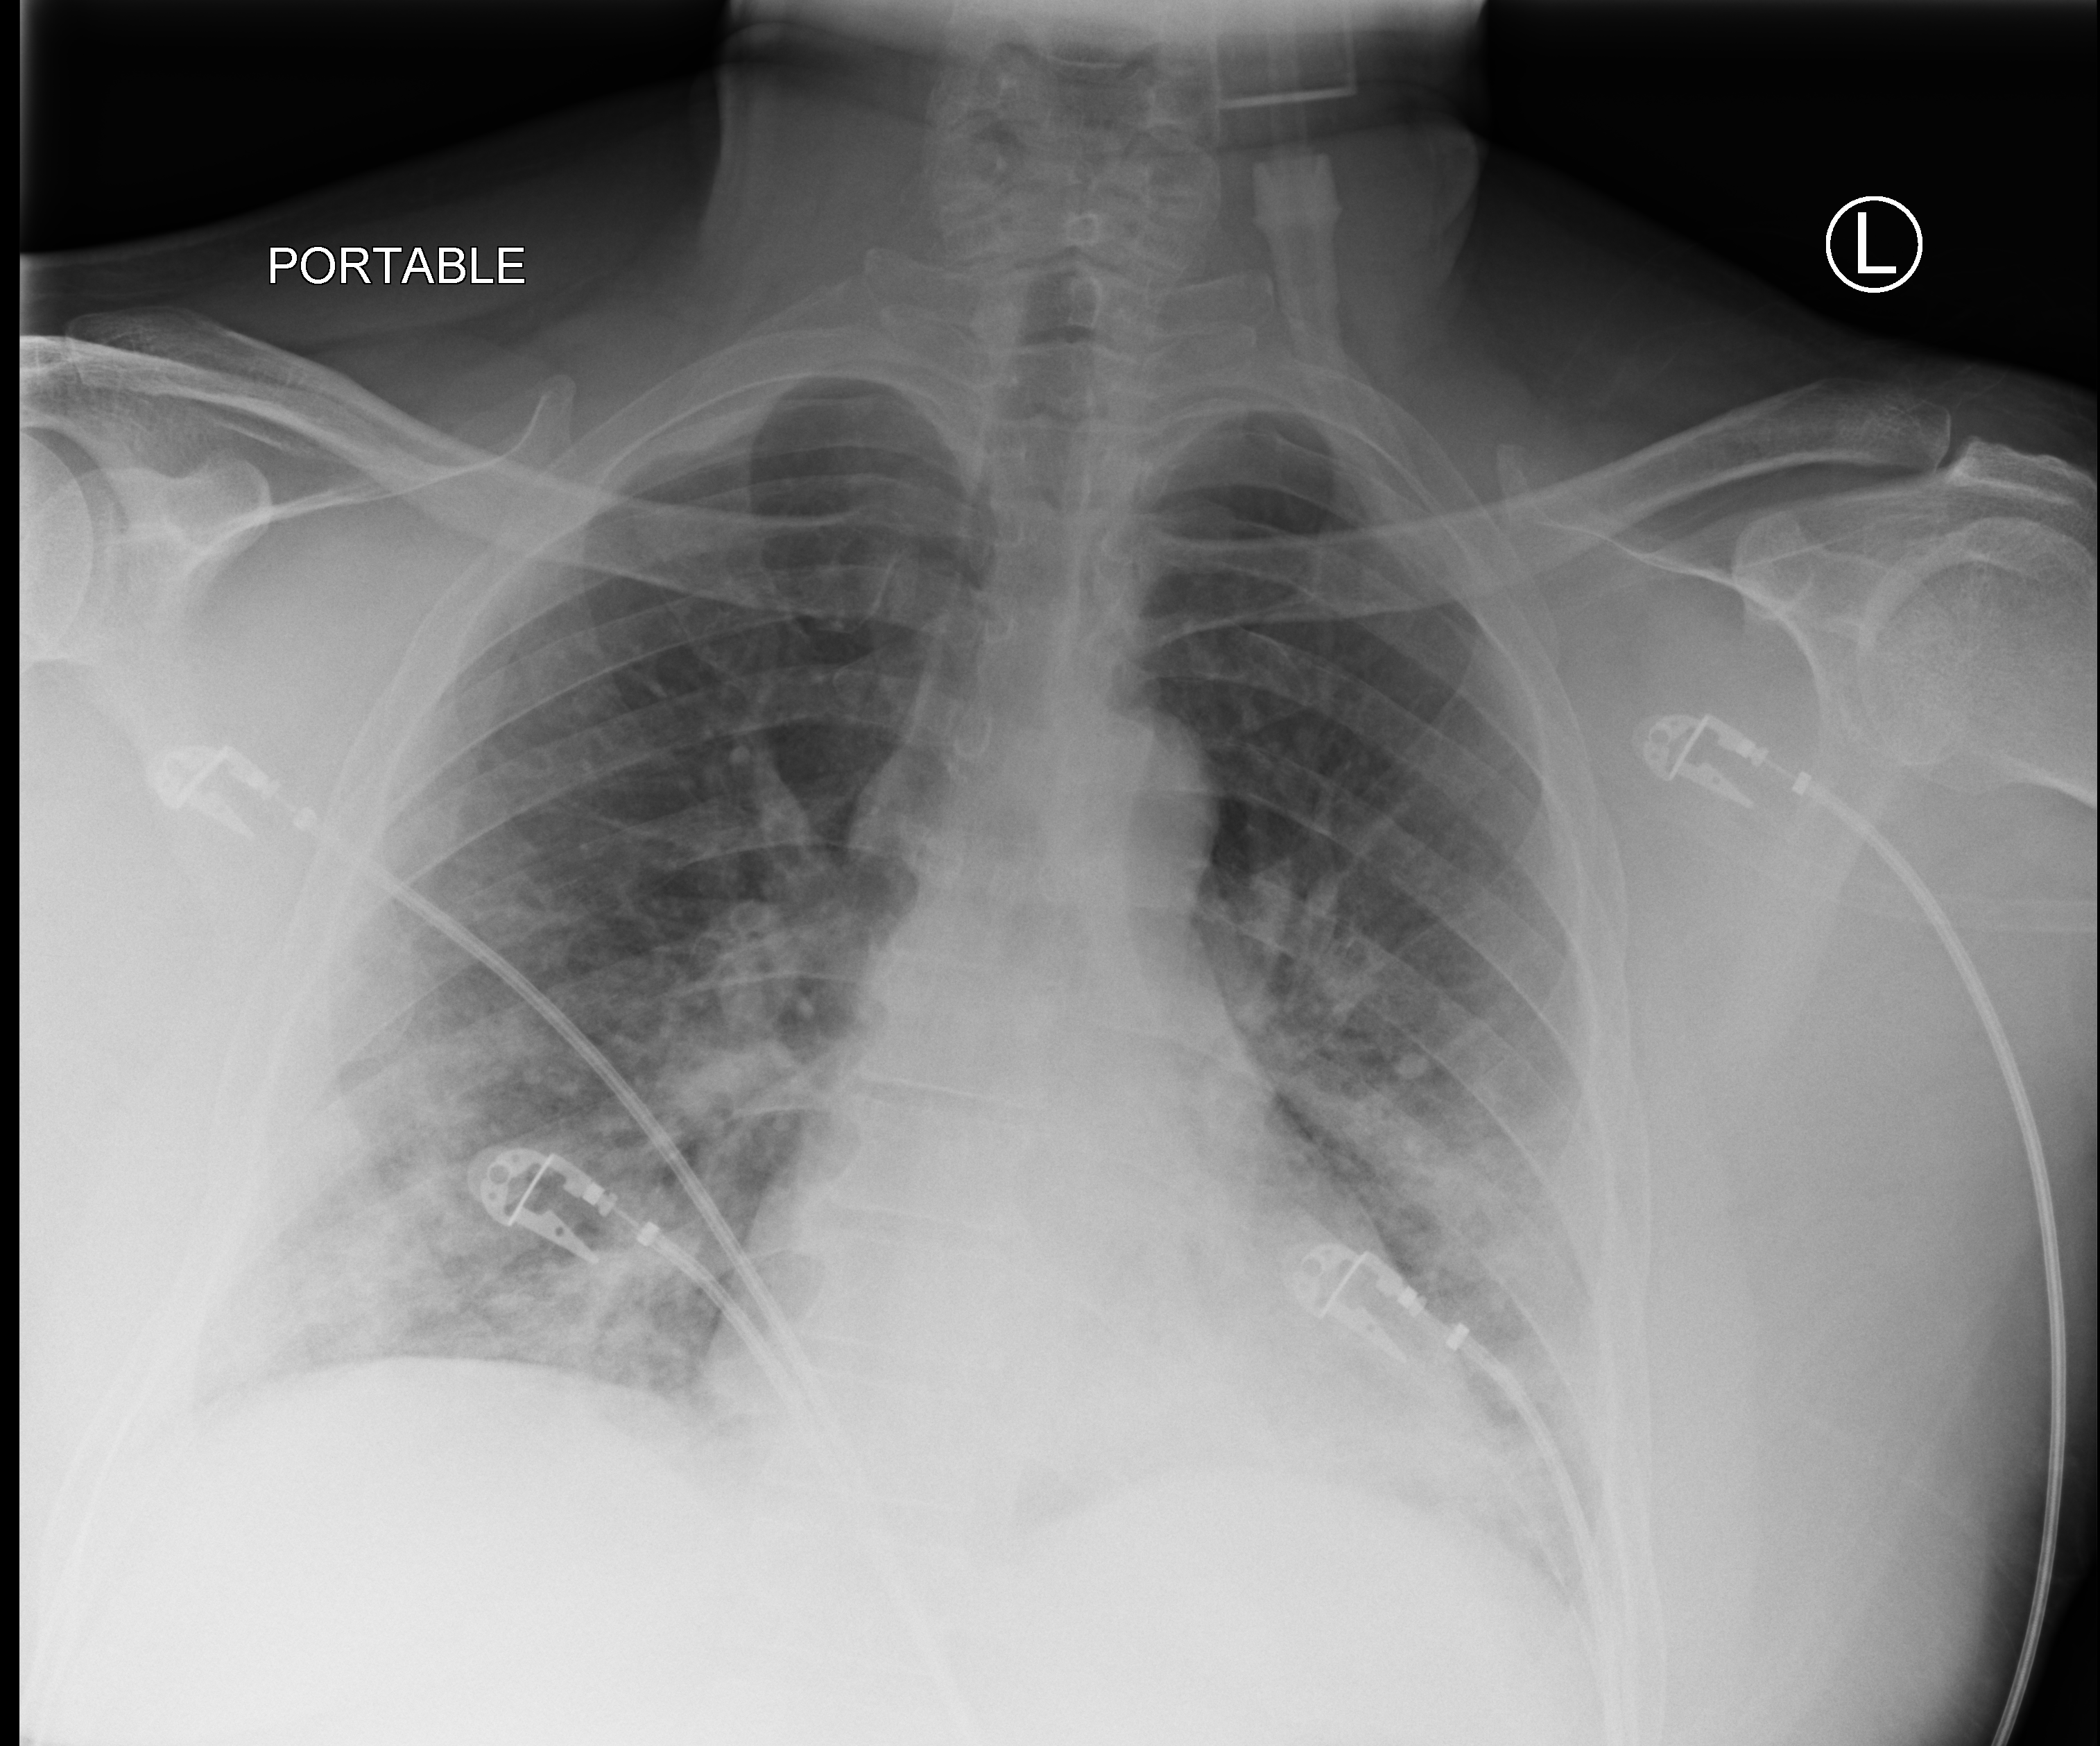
Frontal chest film.
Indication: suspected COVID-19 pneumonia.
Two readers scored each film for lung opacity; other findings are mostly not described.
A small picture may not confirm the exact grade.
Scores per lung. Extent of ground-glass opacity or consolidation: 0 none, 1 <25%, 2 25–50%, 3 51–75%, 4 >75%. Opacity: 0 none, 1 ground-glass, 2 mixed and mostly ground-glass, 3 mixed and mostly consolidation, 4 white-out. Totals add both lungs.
{"reads": [{"right_extent": 3, "right_opacity": 2, "left_extent": 2, "left_opacity": 2}, {"right_extent": 3, "right_opacity": 2, "left_extent": 3, "left_opacity": 2}]}